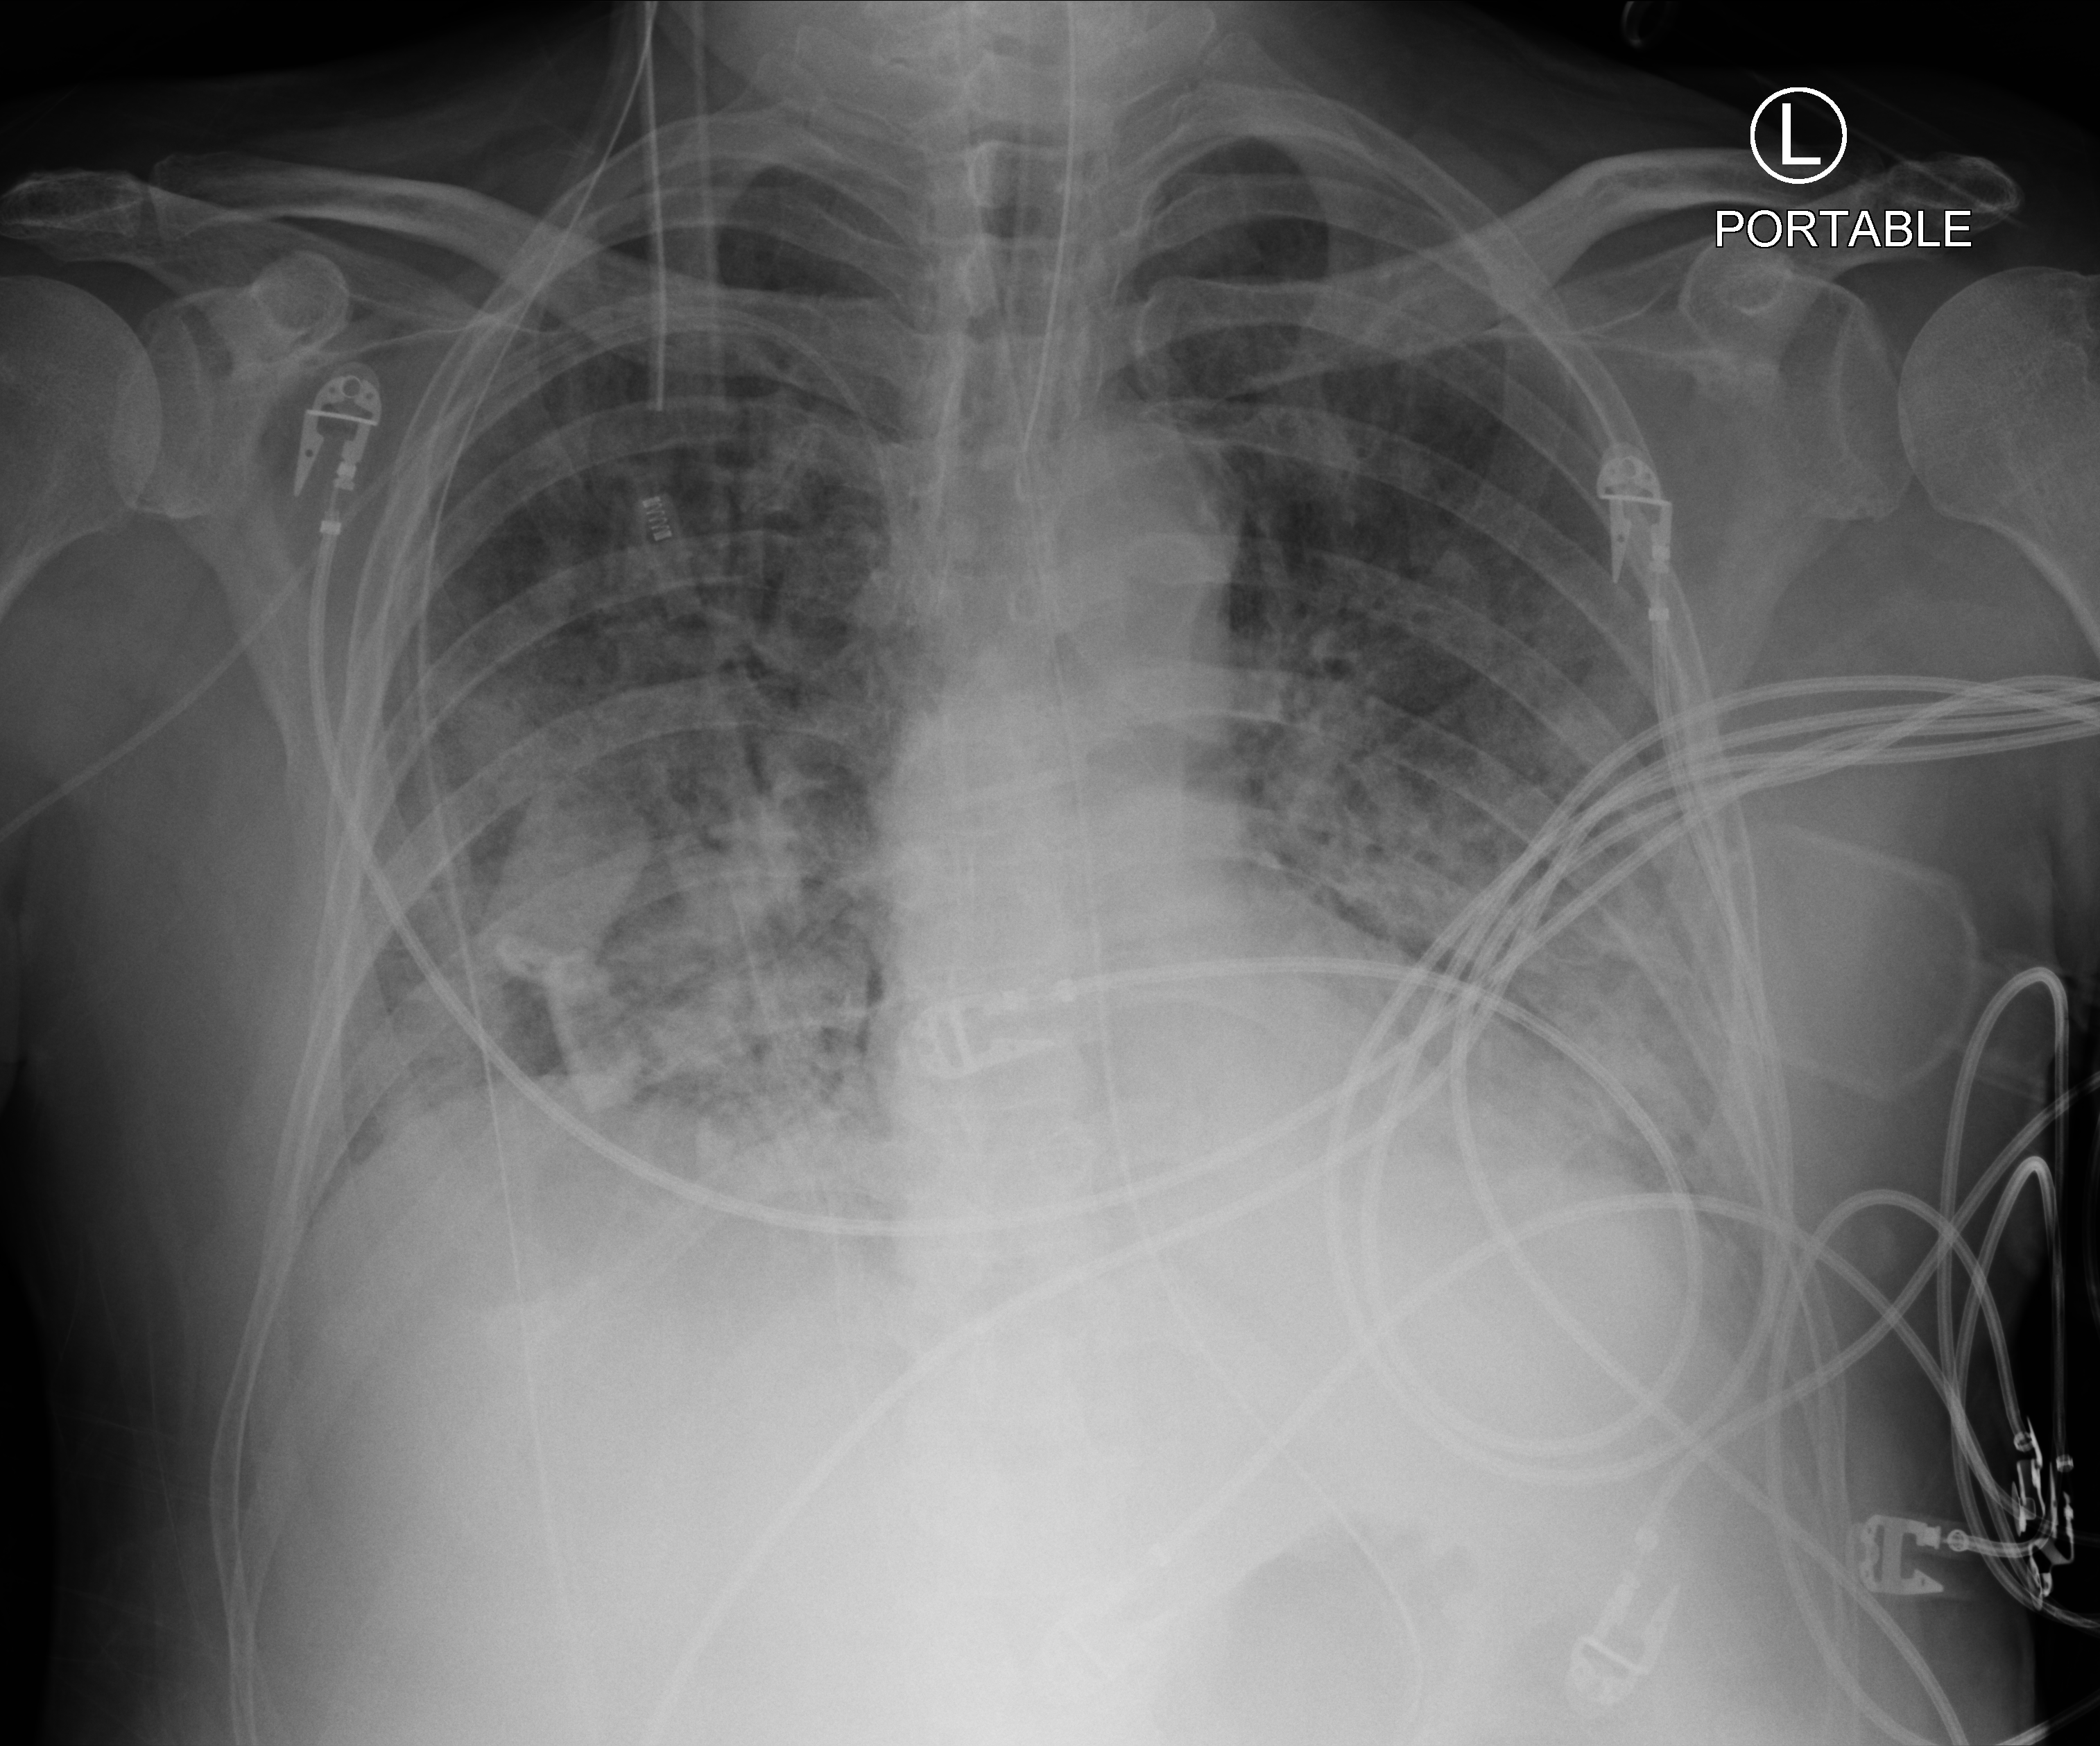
Chest X-ray, frontal view.
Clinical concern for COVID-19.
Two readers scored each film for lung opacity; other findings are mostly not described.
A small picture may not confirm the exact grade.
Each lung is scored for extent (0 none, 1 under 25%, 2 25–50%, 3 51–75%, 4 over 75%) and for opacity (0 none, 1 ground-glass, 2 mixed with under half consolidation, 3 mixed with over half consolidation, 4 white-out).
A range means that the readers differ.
Right lung extent 3–4, opacity 2–3; left lung extent 3–4, opacity 2–3. Mean totals: extent 7 of 8, opacity 5 of 8.